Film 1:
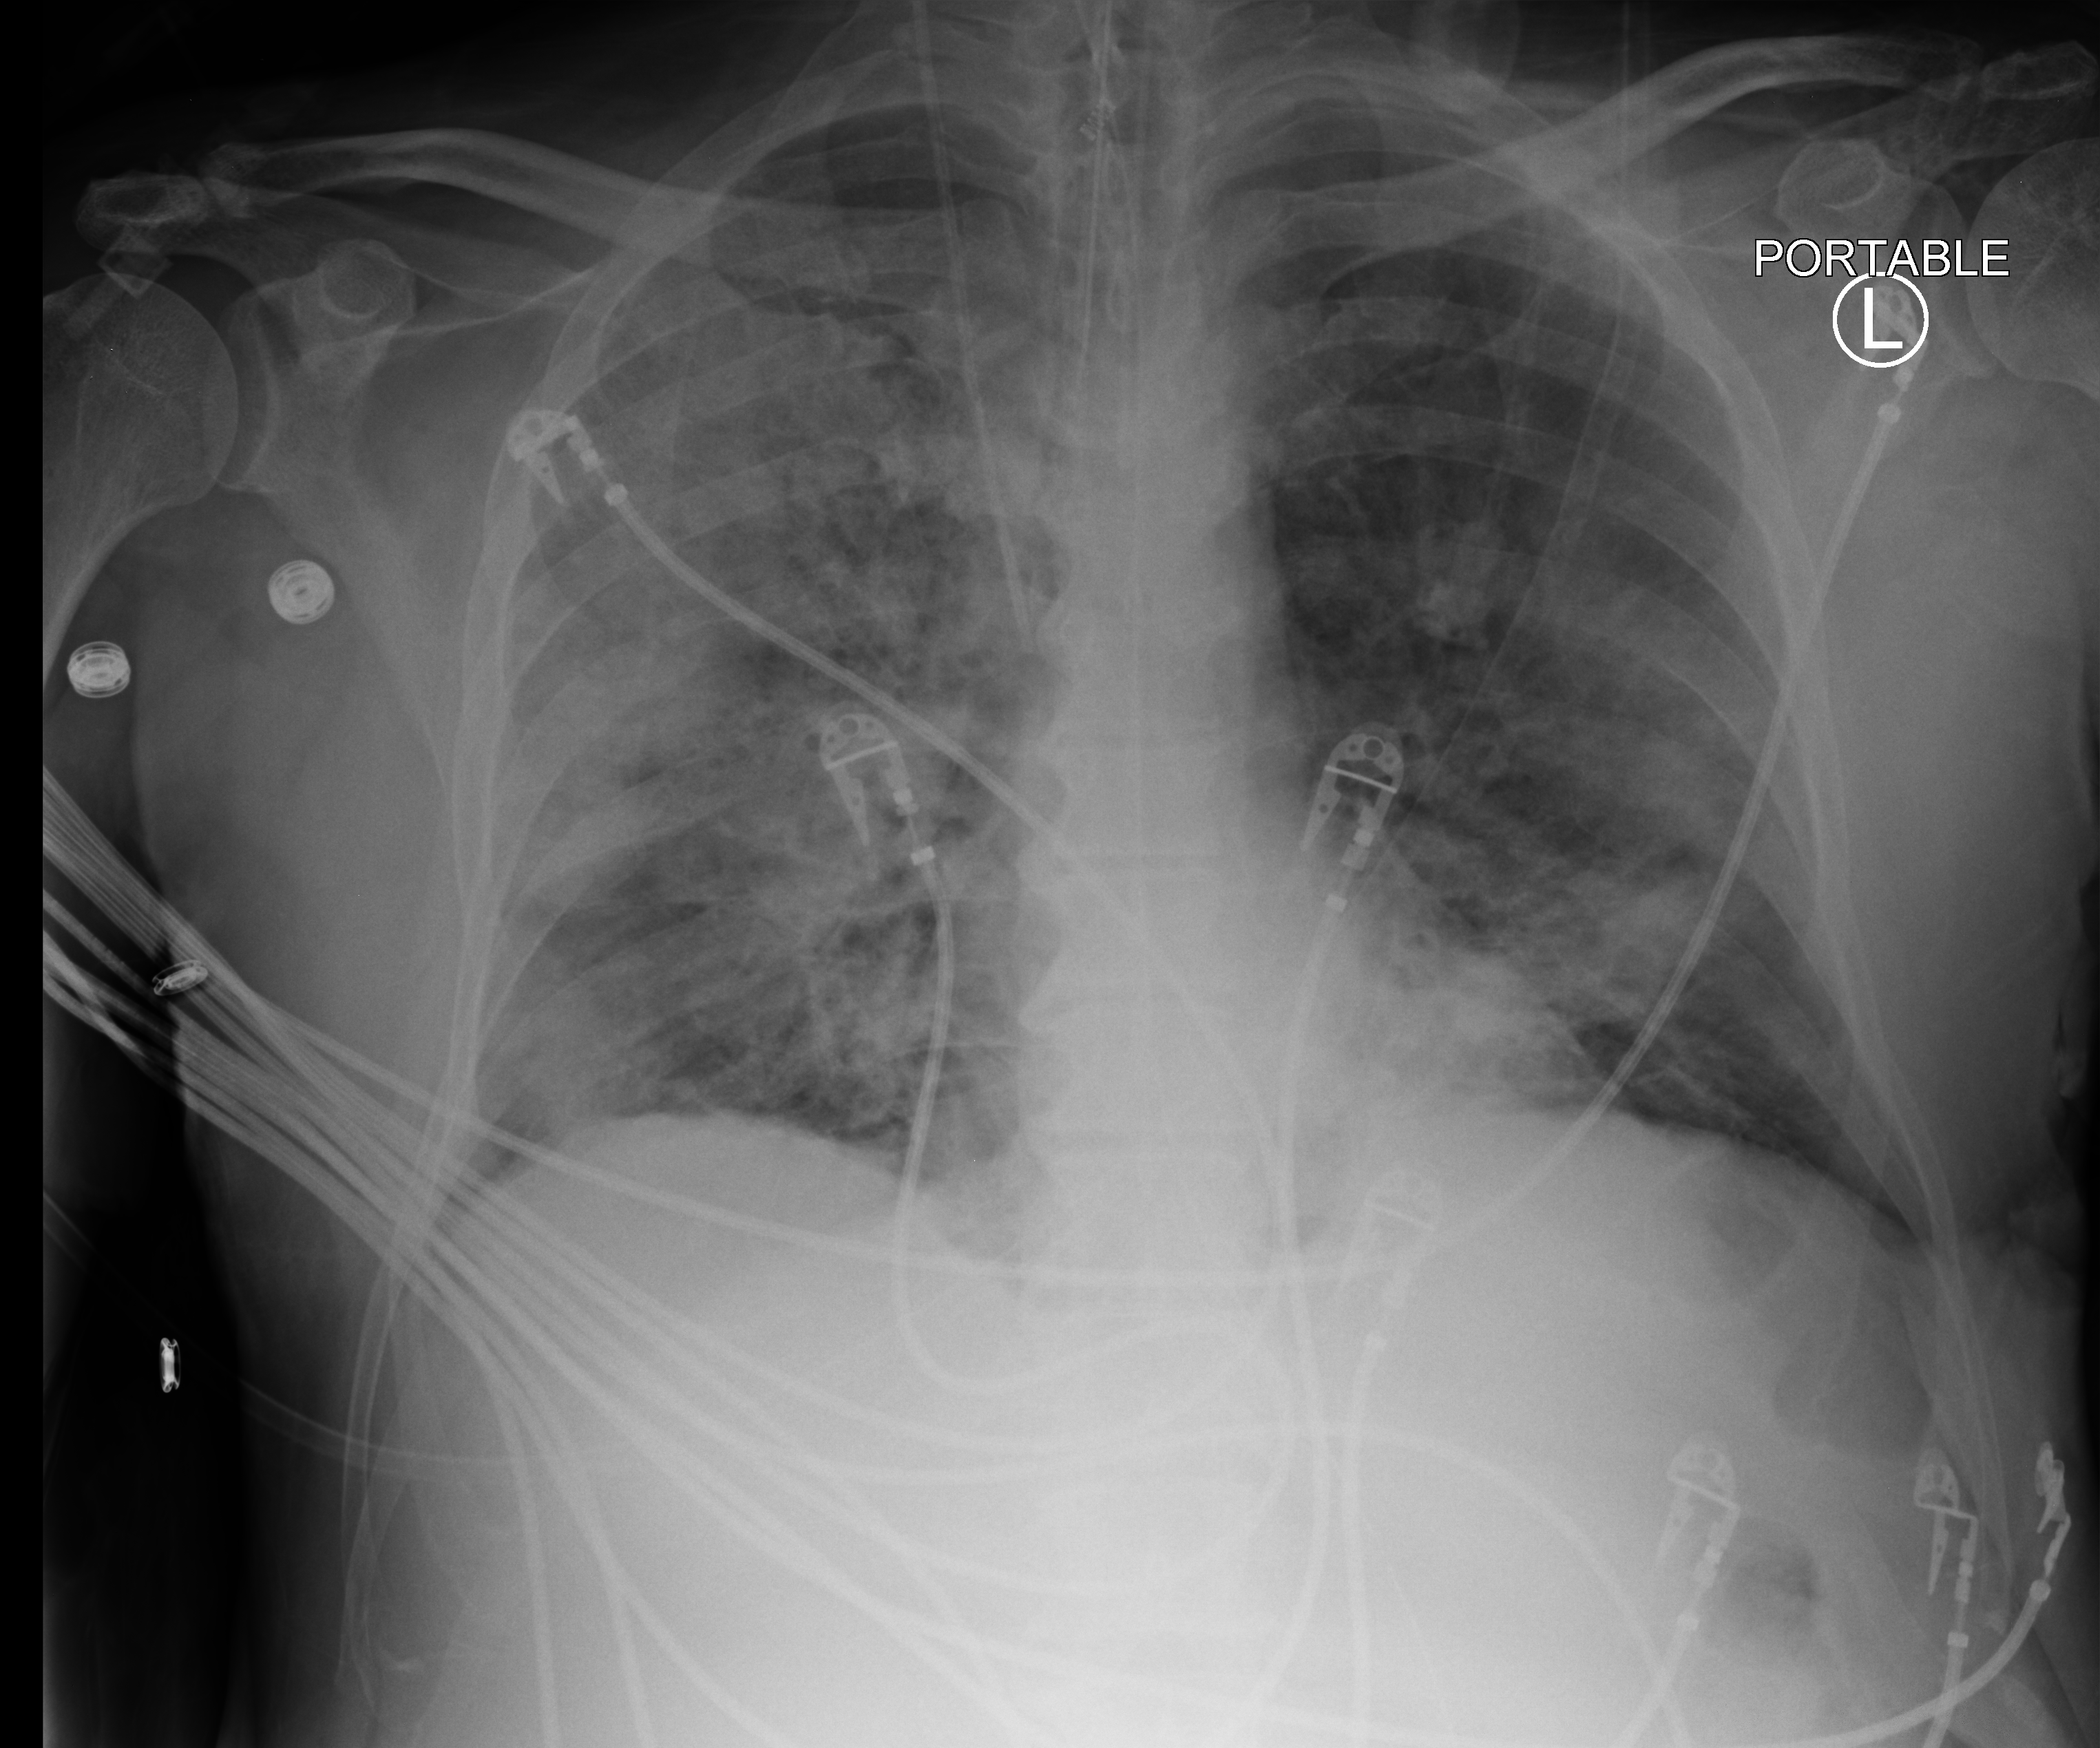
Frontal chest film.
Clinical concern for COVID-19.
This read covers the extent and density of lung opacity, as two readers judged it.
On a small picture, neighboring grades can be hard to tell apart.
Right lung: mixed opacity, mostly consolidation, involving over 75%. Left lung: mixed opacity, mostly ground-glass, involving 51–100% (readers differ).
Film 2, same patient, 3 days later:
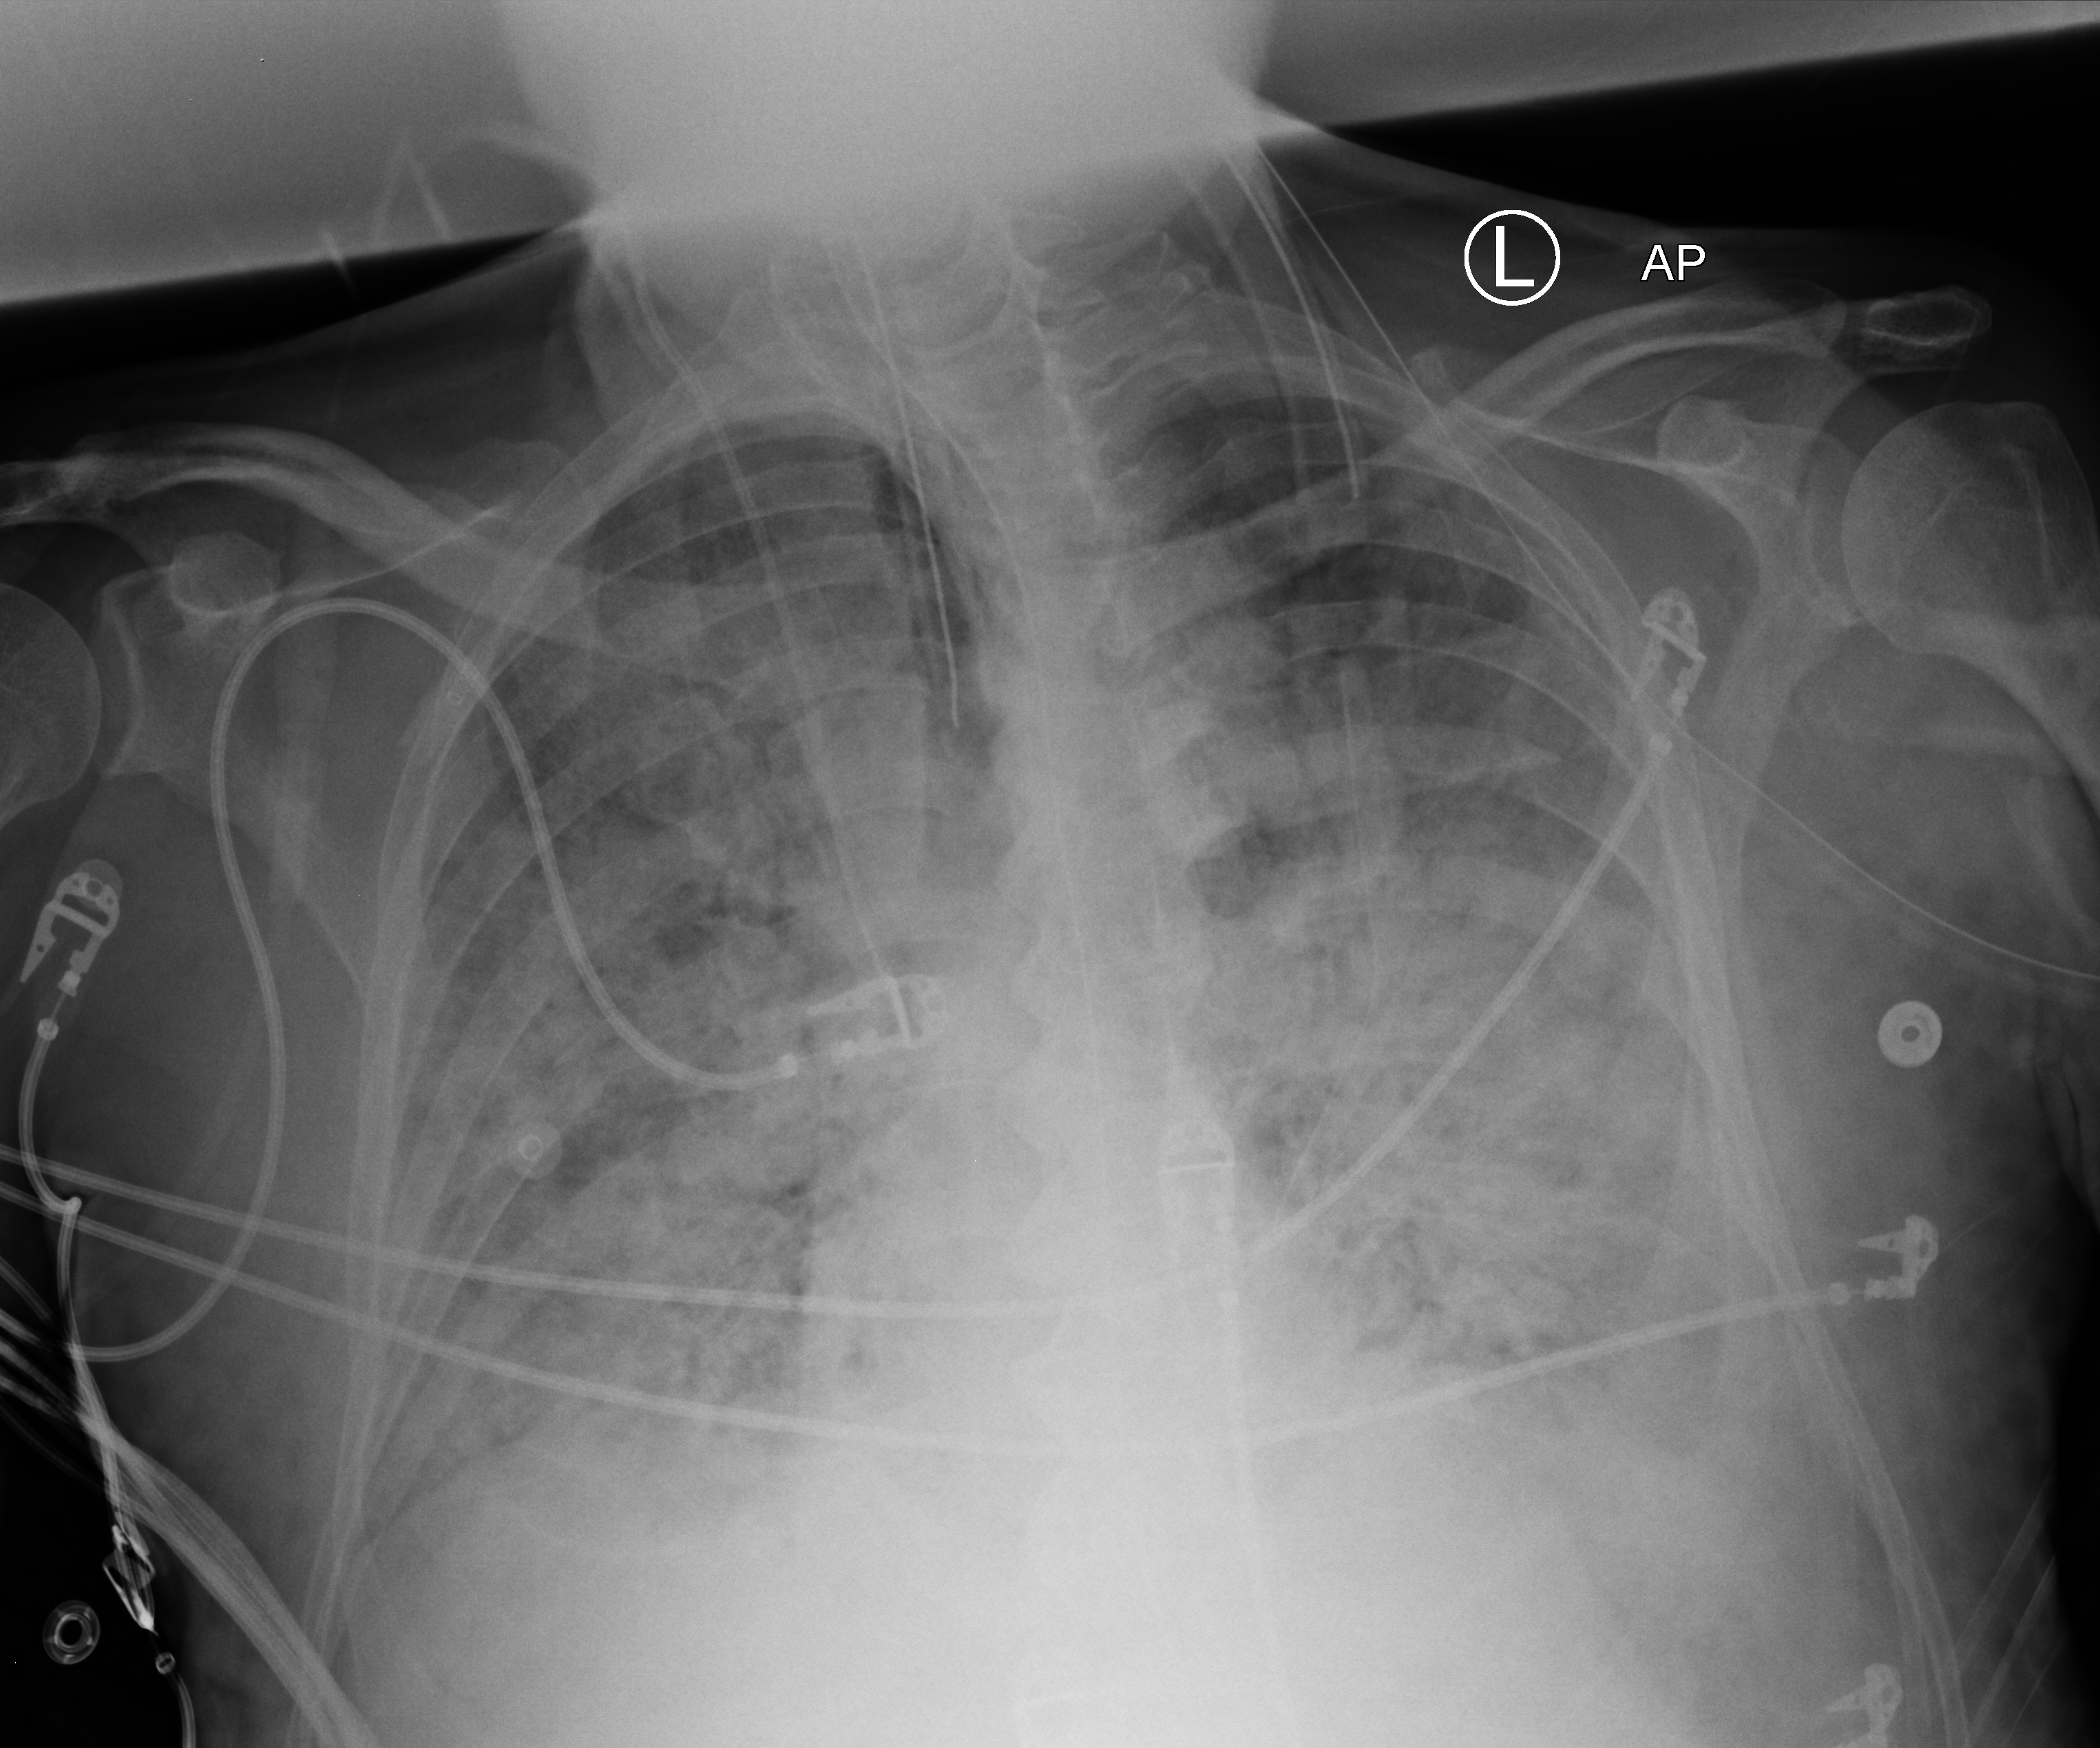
Right lung: mixed opacity, mostly consolidation, involving over 75%. Left lung: mixed opacity, mostly consolidation, involving over 75%.
Mean total extent rose from 7.5 of 8 on the first film to 8 on the last.